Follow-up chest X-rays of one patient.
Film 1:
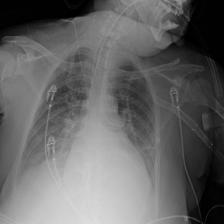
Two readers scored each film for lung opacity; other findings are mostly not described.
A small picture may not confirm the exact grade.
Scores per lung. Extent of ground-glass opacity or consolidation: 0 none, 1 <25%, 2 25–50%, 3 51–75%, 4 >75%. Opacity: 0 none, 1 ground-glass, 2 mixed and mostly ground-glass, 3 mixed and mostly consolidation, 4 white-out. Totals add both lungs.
Reader 1: extent right 2, left 2 (total 4); opacity right 1, left 2 (total 3).
Reader 2: extent right 3, left 3 (total 6); opacity right 2, left 2 (total 4).
Note: possible pleural effusions.
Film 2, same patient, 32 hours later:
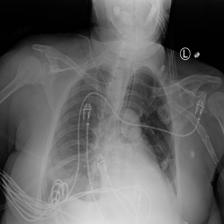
Reader 1: extent right 2, left 2 (total 4); opacity right 1, left 2 (total 3).
Reader 2: extent right 2, left 2 (total 4); opacity right 1, left 2 (total 3).
Note: markedly rotated film.
Mean total extent fell from 5 of 8 on the first film to 4 on the last.